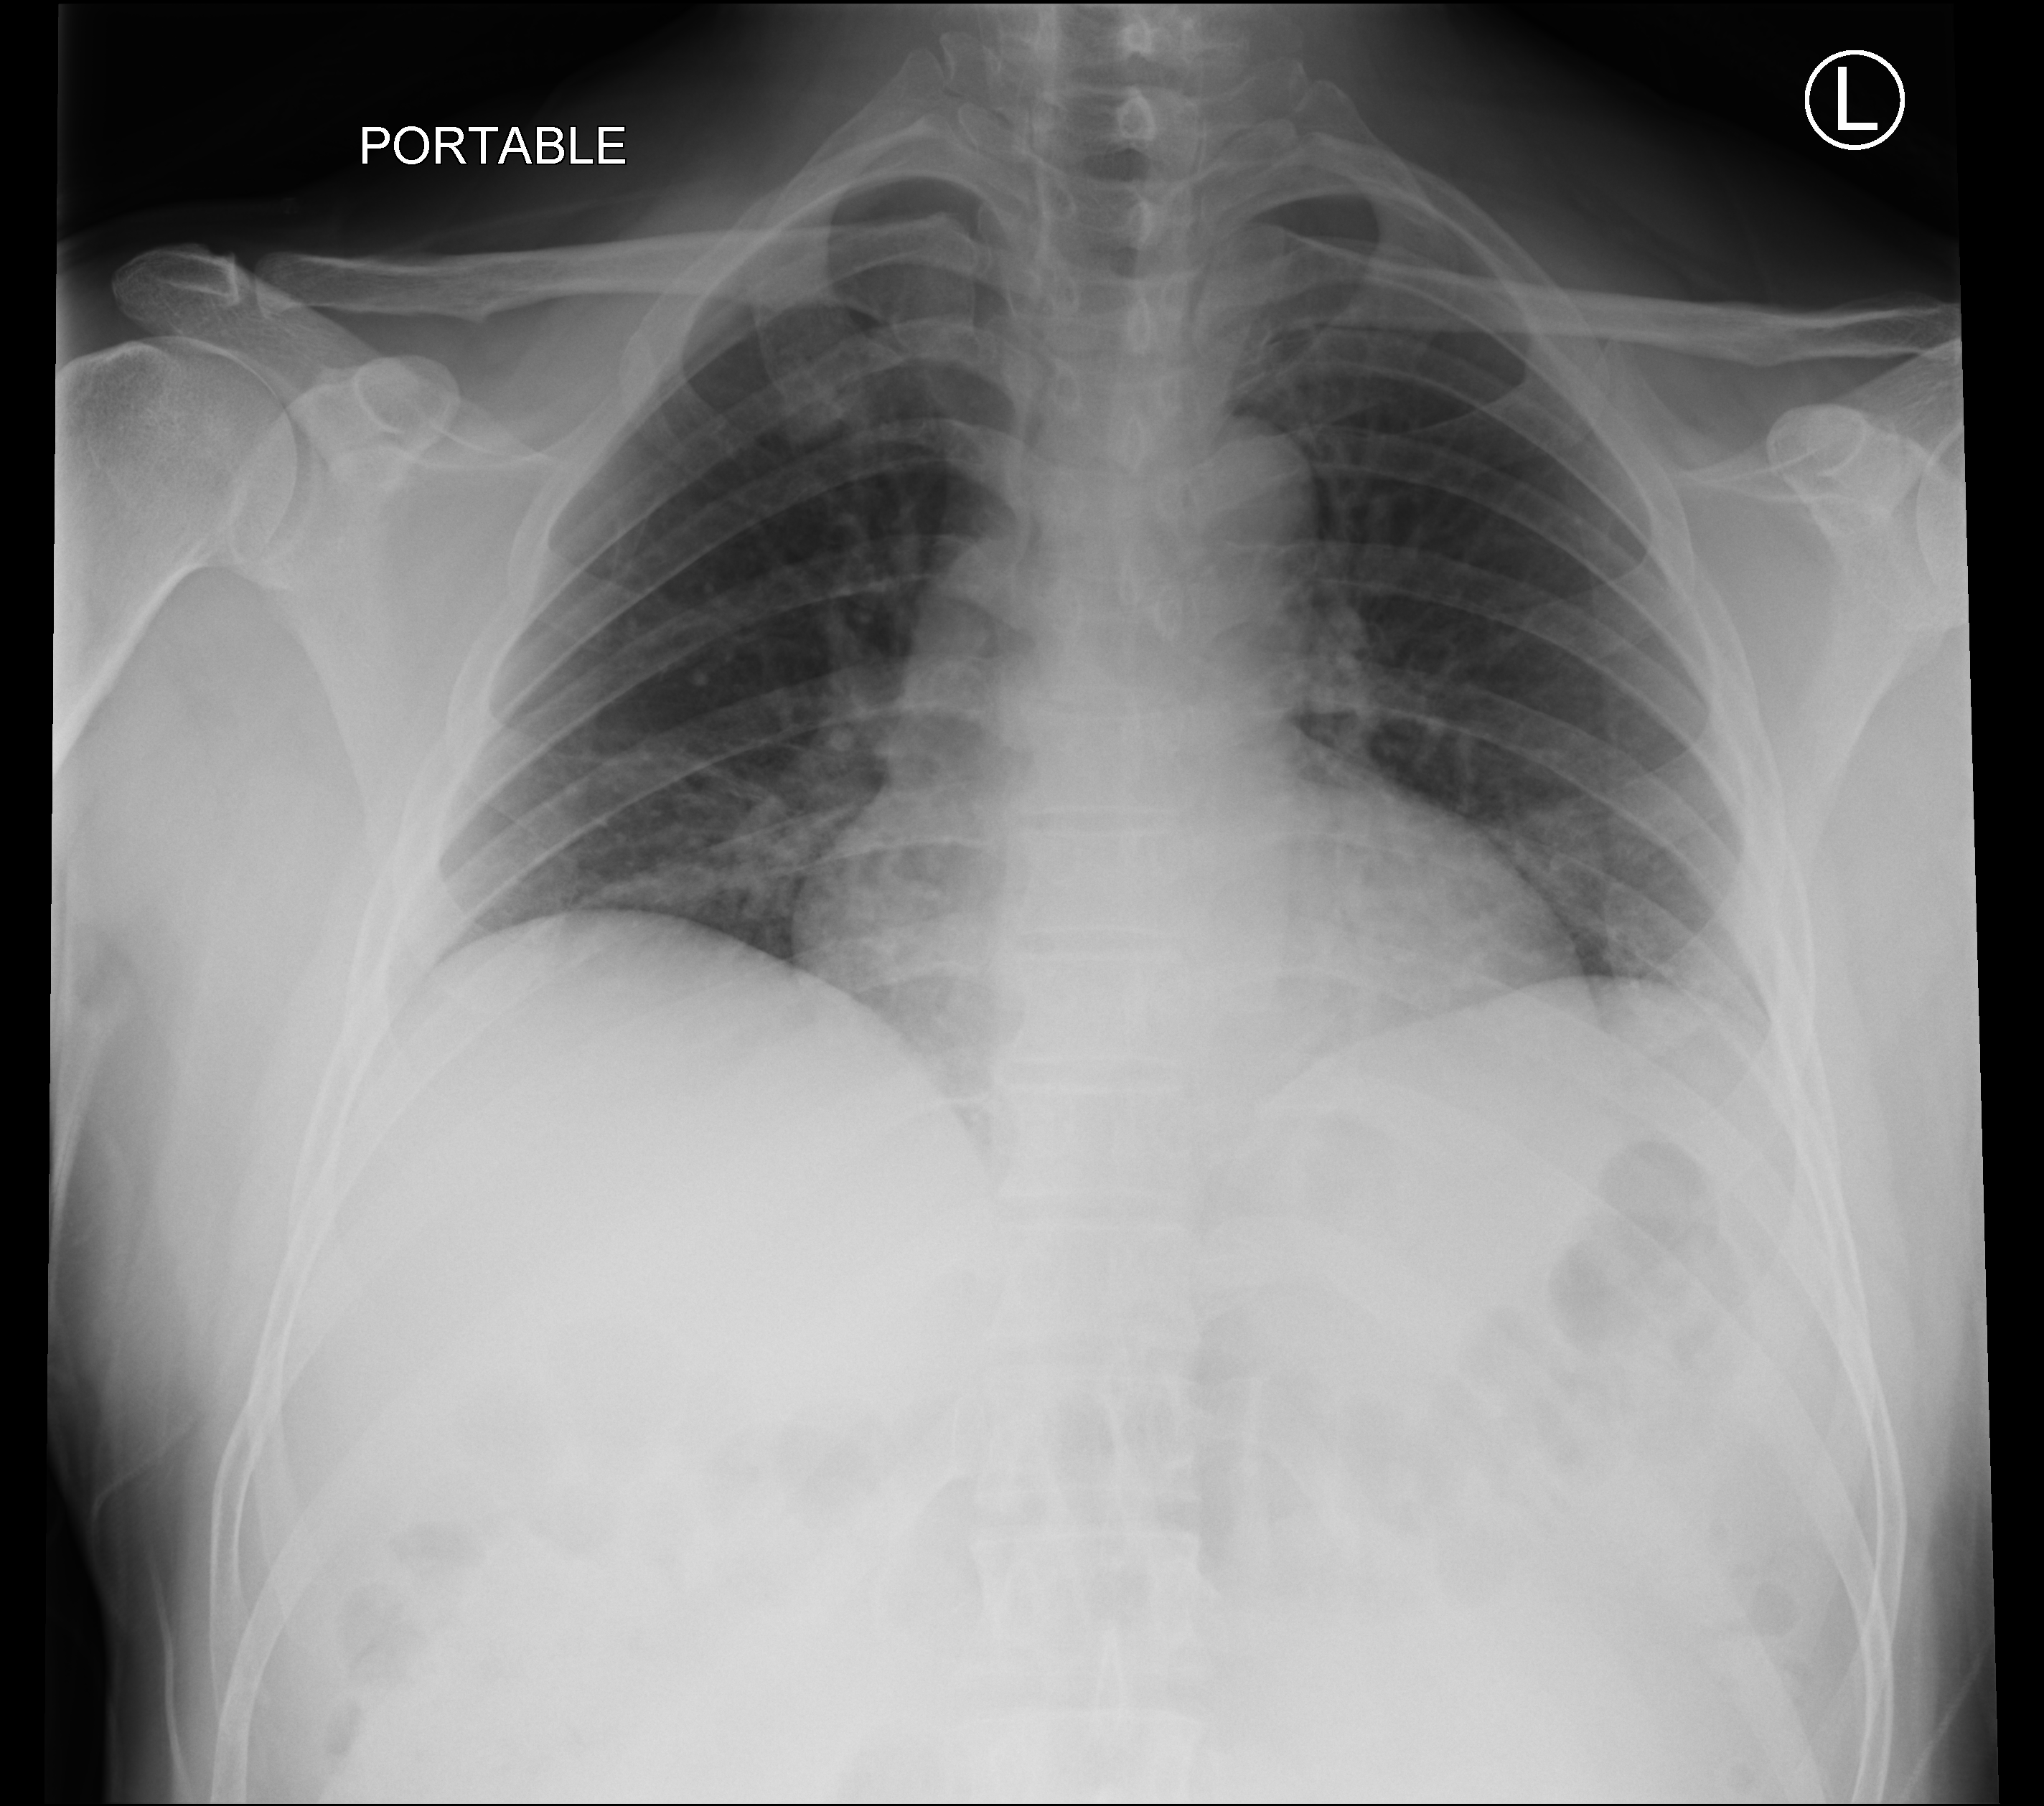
Frontal chest radiograph.
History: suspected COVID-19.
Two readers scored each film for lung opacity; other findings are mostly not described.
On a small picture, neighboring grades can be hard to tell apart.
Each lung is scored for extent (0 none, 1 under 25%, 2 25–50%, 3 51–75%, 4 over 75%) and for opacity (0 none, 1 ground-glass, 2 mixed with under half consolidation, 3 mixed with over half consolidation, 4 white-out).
Reader 1: extent right 0, left 1 (total 1); opacity right 0, left 1 (total 1).
Reader 2: extent right 1, left 1 (total 2); opacity right 1, left 1 (total 2).